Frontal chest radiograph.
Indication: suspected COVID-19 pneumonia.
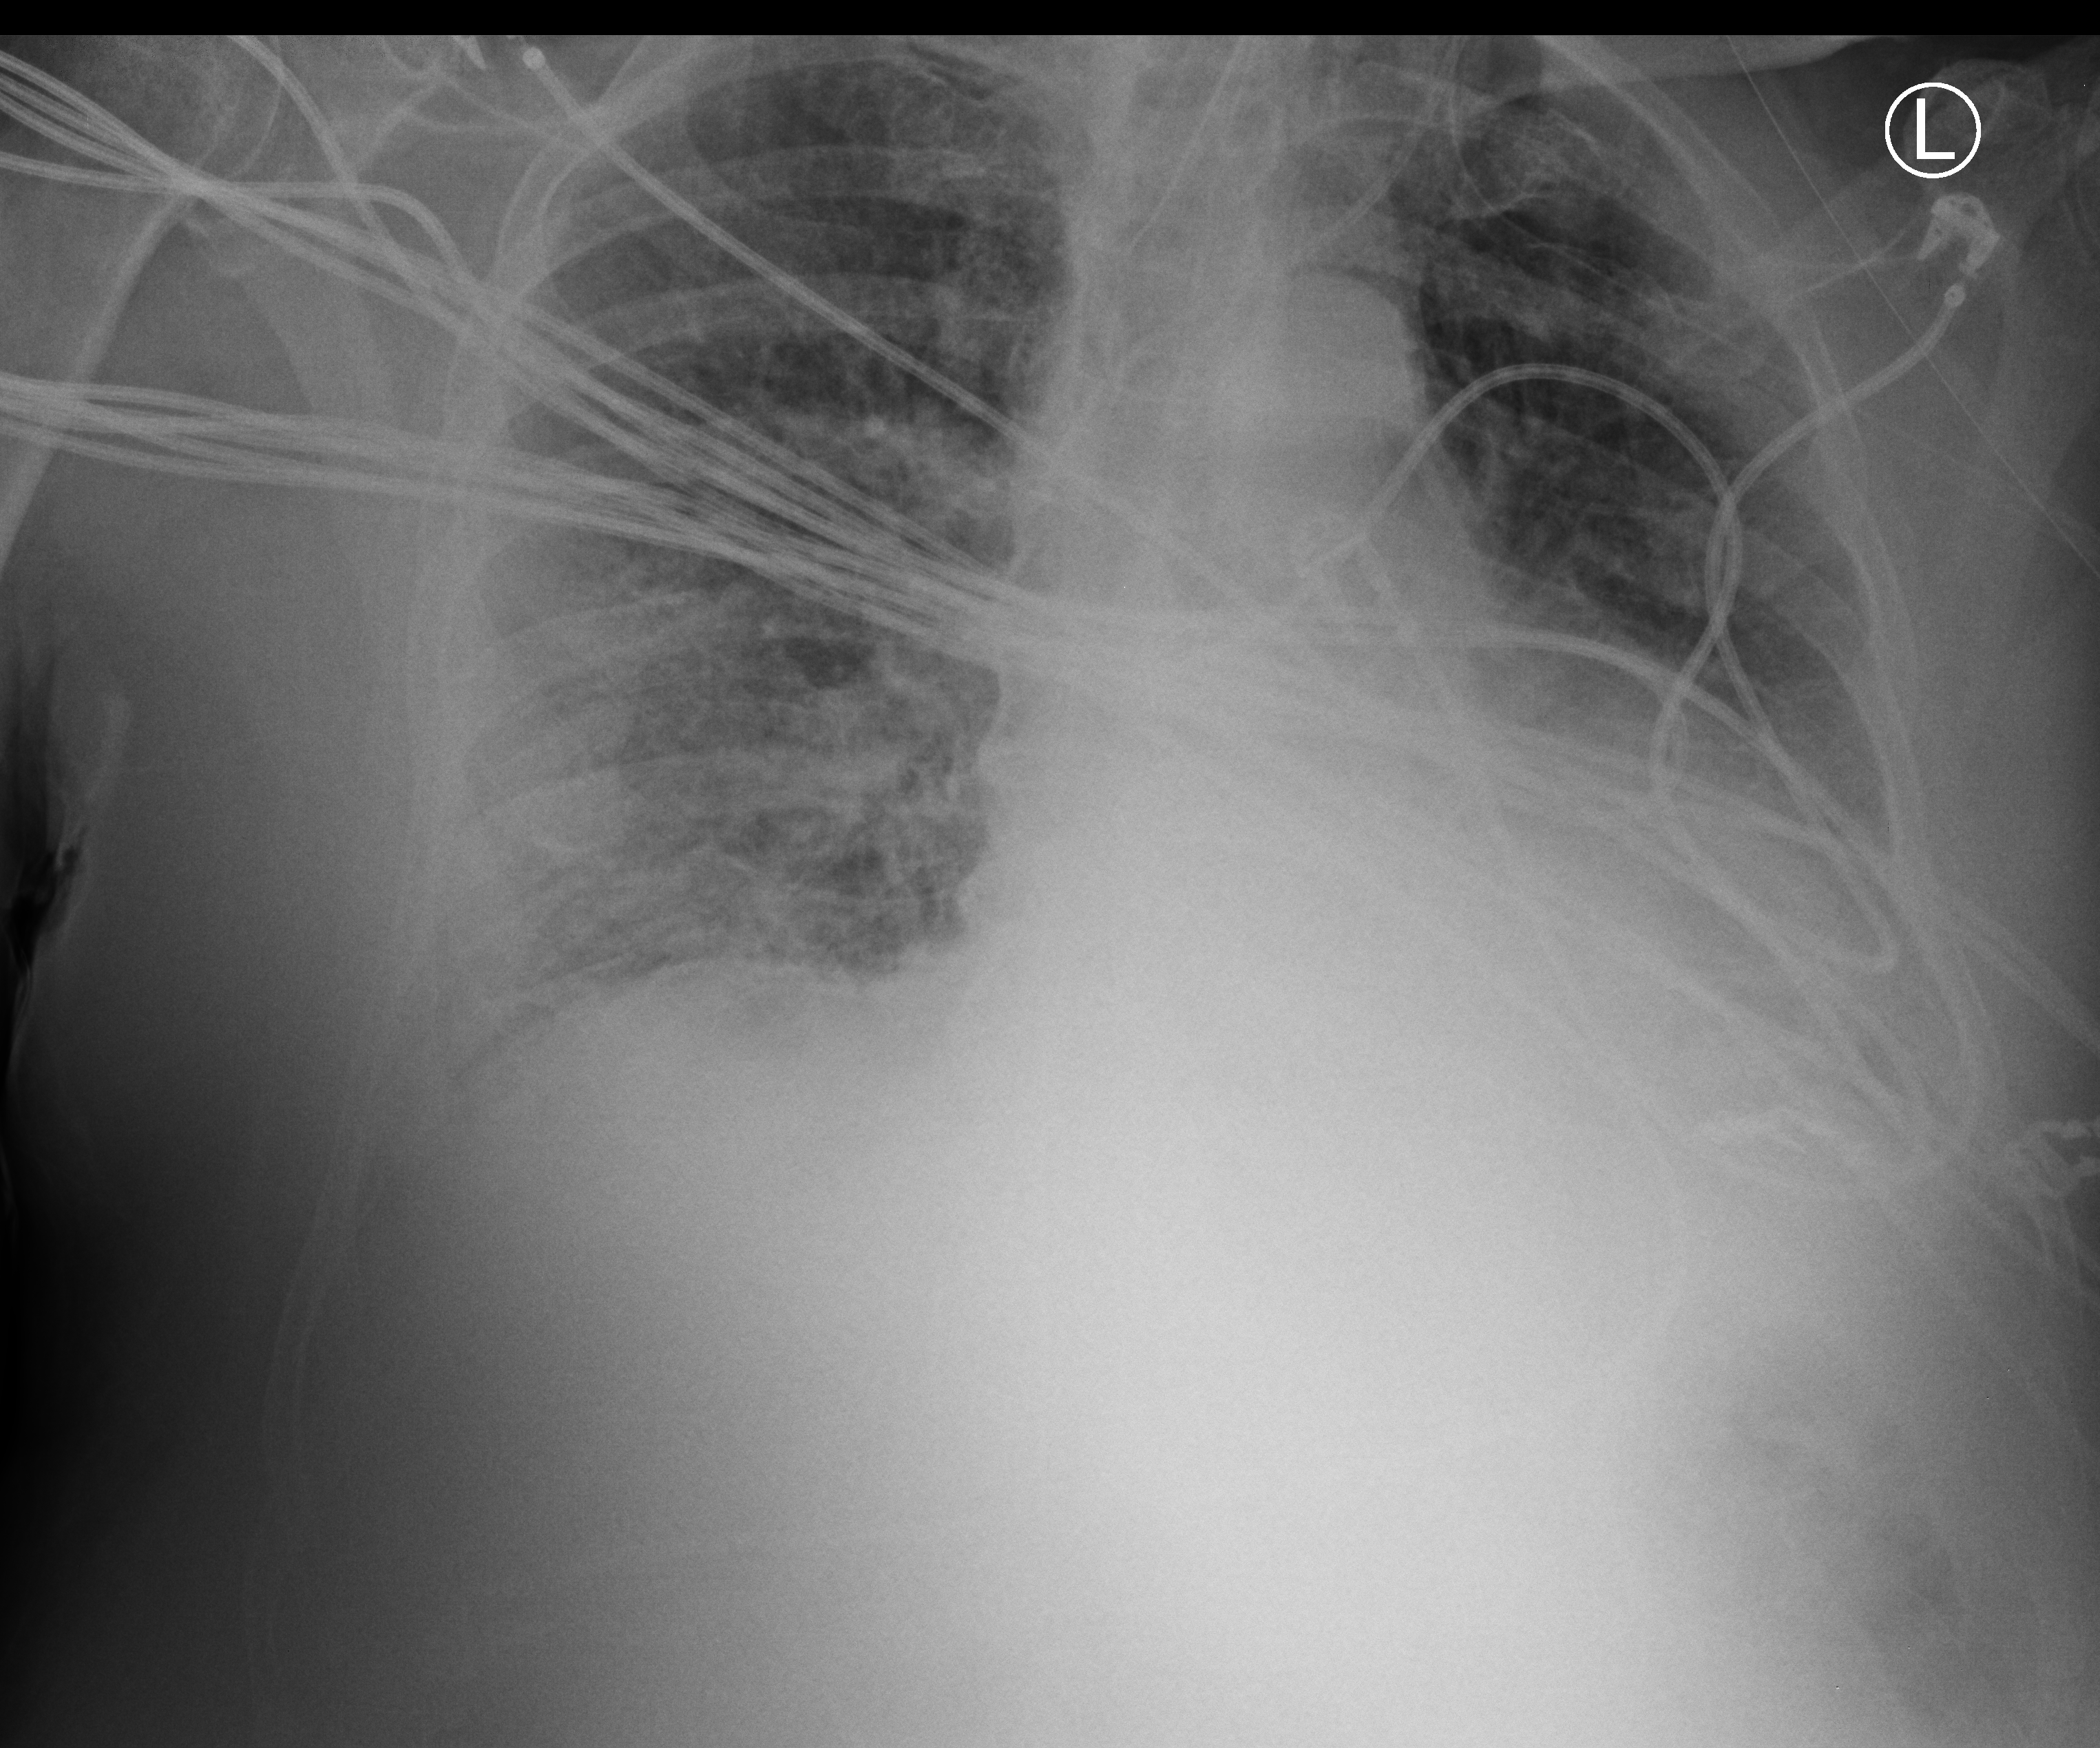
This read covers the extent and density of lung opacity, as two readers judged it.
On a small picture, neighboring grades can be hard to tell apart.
Right lung: ground-glass opacity, involving 25–50%. Left lung: one reader saw ground-glass opacity, involving 25–50%; the other saw mixed opacity, mostly ground-glass, involving under 25%.